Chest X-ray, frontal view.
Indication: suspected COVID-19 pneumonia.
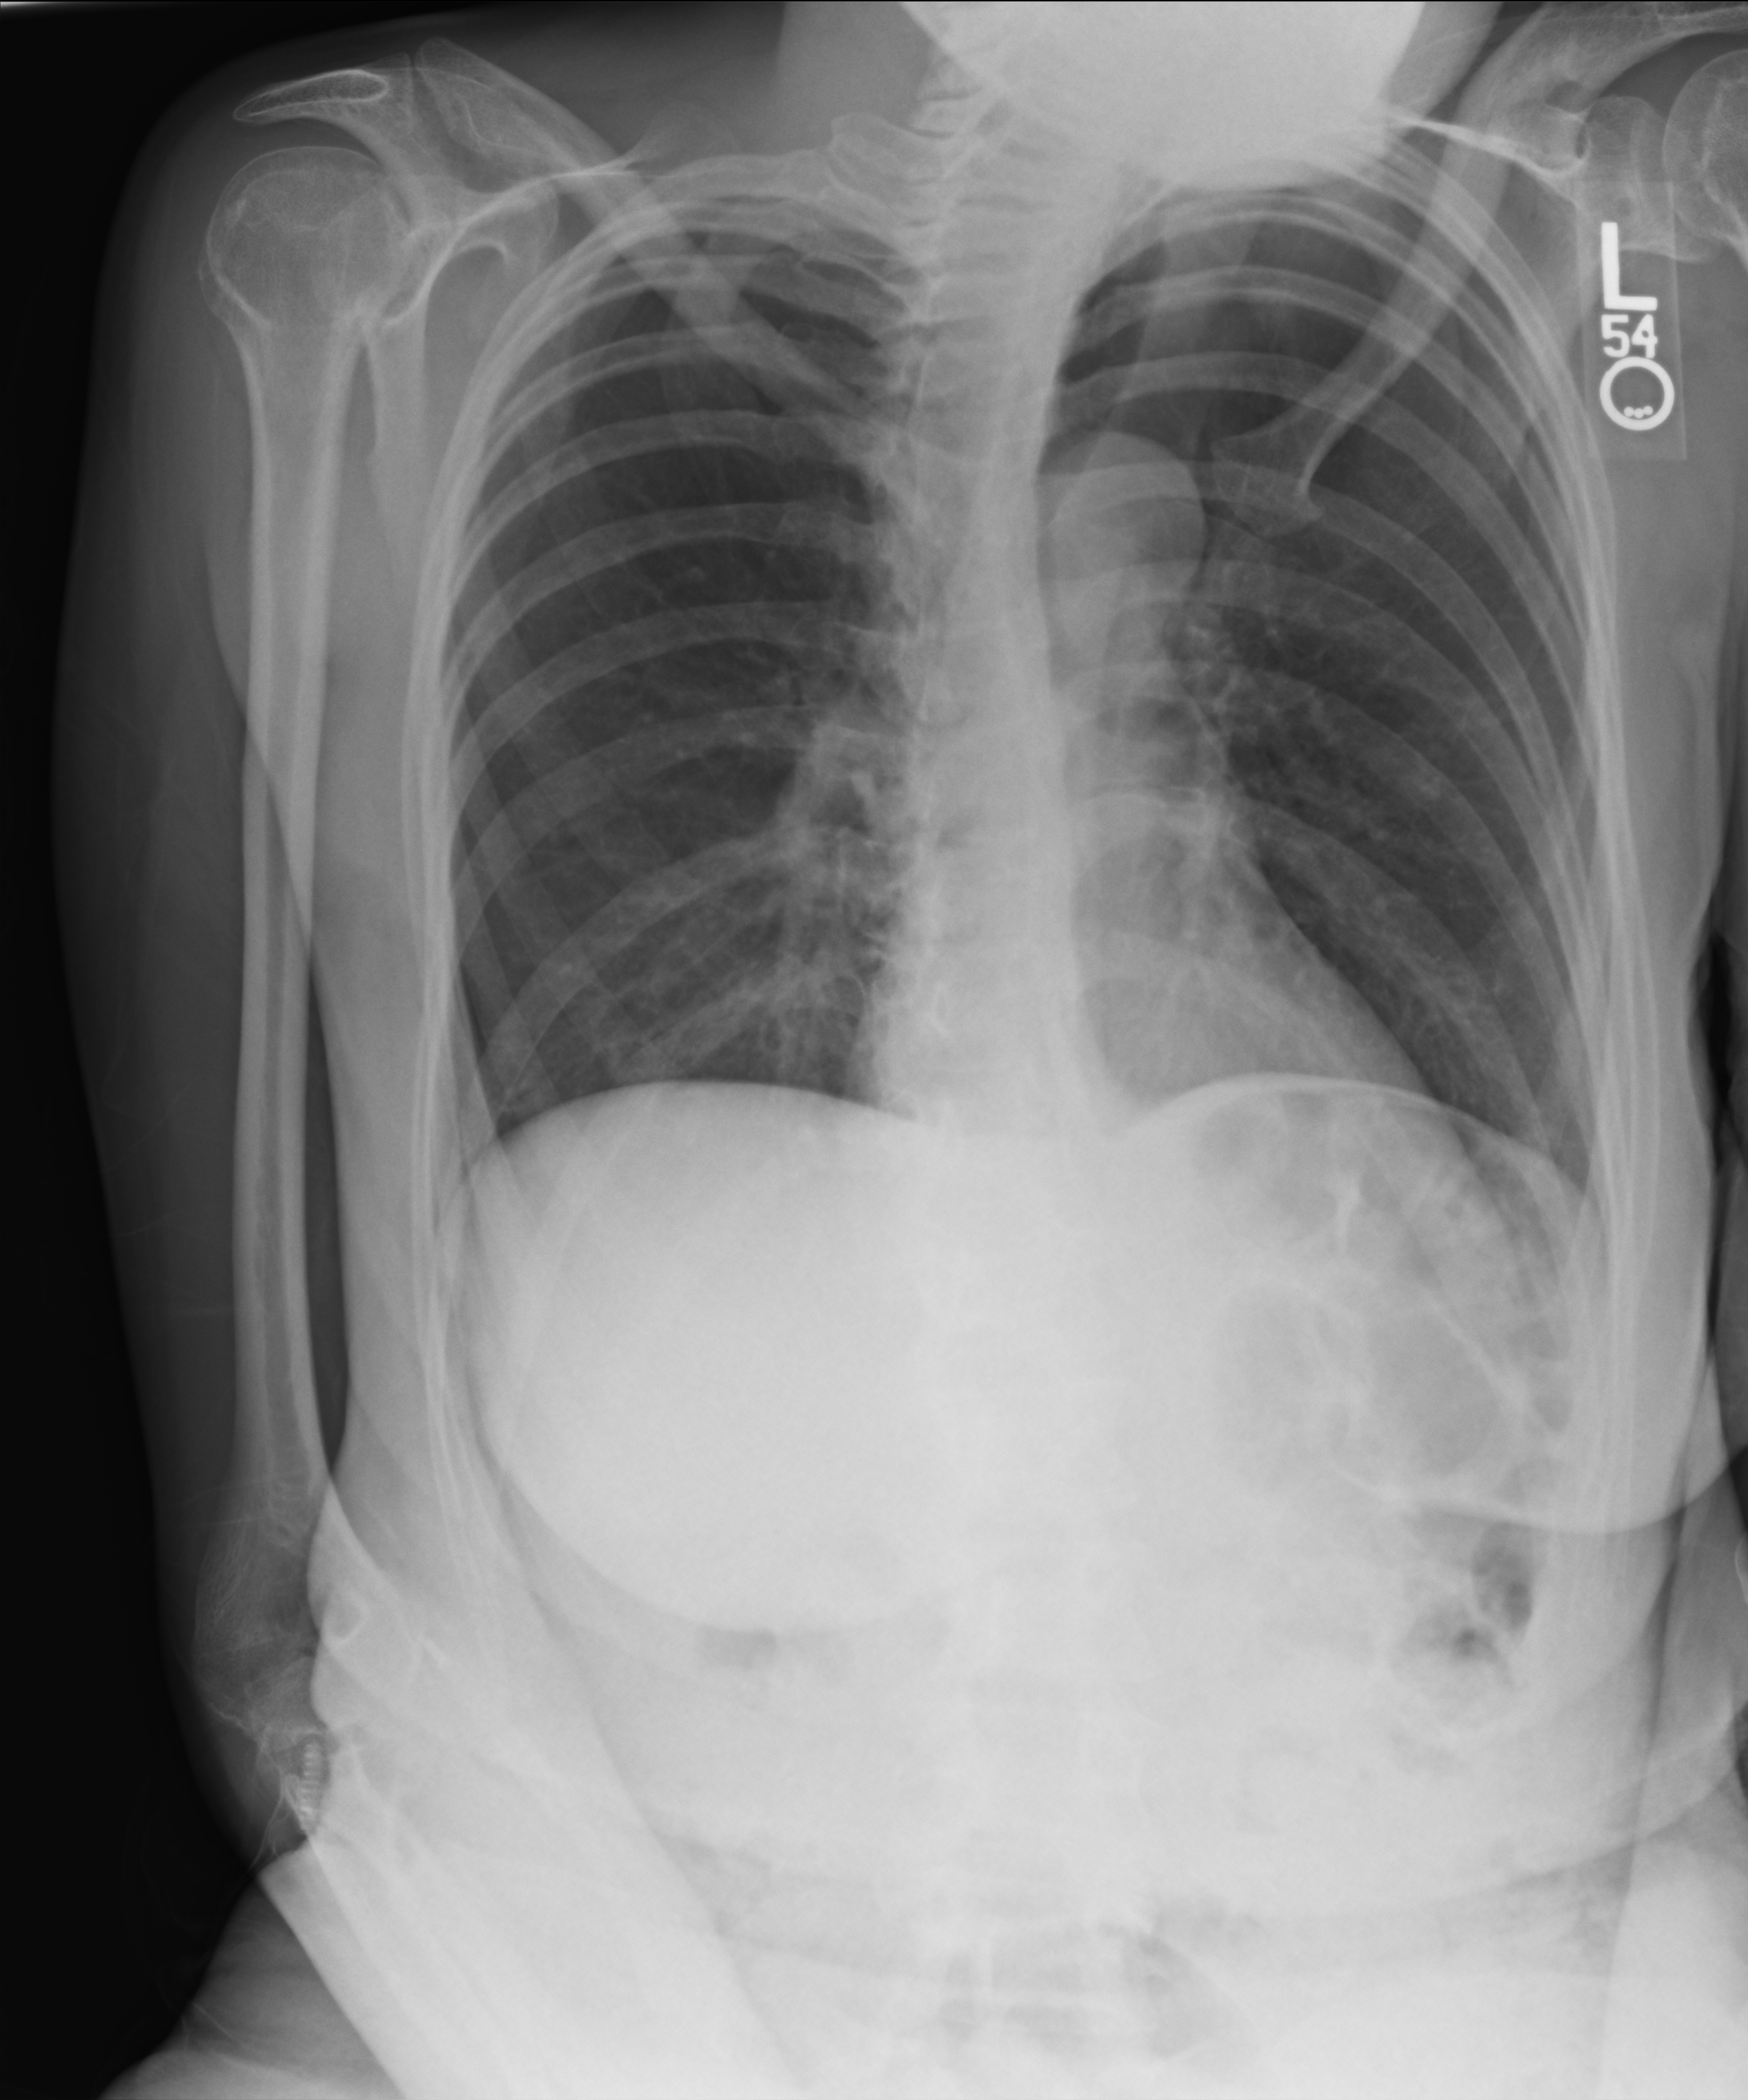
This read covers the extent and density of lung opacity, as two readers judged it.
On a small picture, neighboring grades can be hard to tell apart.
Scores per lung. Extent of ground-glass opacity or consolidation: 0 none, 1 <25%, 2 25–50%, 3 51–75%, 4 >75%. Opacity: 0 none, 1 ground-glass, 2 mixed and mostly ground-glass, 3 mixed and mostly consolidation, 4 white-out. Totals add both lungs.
Reader 1: extent right 0, left 0 (total 0); opacity right 0, left 0 (total 0).
Reader 2: extent right 0, left 1 (total 1); opacity right 0, left 1 (total 1).